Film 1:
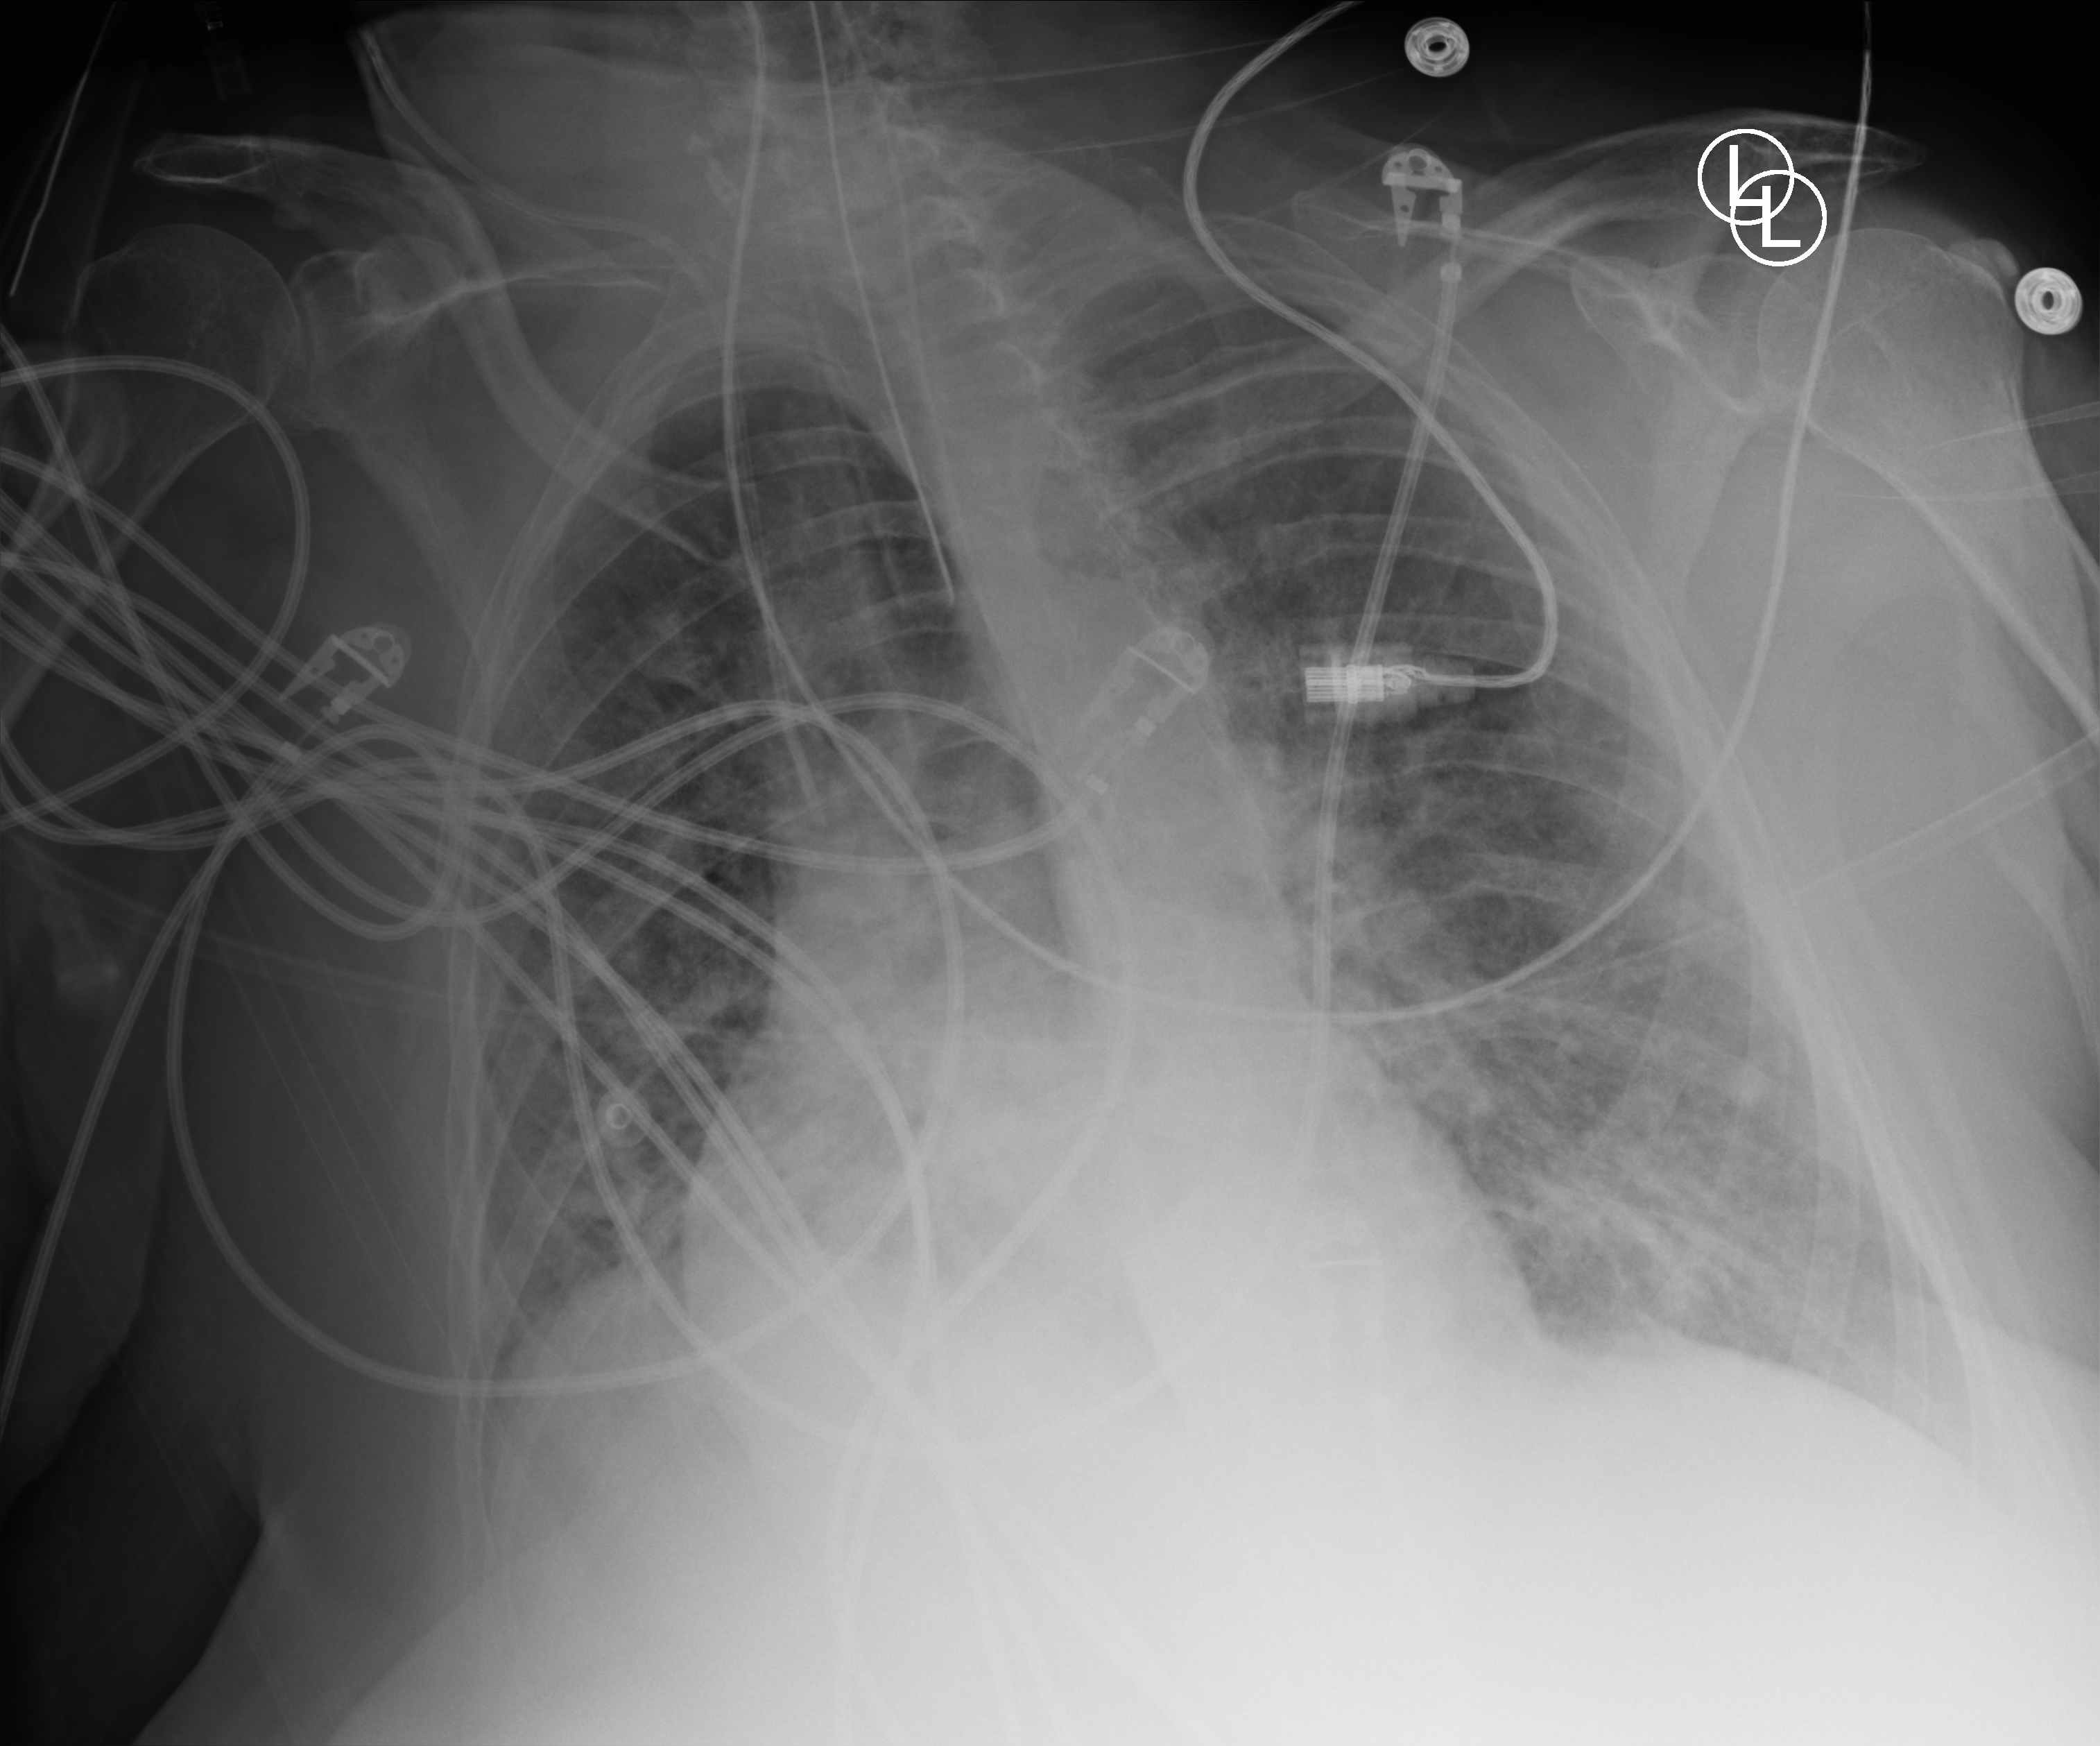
Chest X-ray, frontal view.
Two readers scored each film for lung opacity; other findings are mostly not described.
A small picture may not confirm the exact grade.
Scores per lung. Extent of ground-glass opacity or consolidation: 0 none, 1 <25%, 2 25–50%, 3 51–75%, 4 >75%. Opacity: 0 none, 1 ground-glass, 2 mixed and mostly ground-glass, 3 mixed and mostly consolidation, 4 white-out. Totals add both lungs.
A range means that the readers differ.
Right lung extent 3, opacity 1–2; left lung extent 3, opacity 1–2. Mean totals: extent 6 of 8, opacity 3 of 8.
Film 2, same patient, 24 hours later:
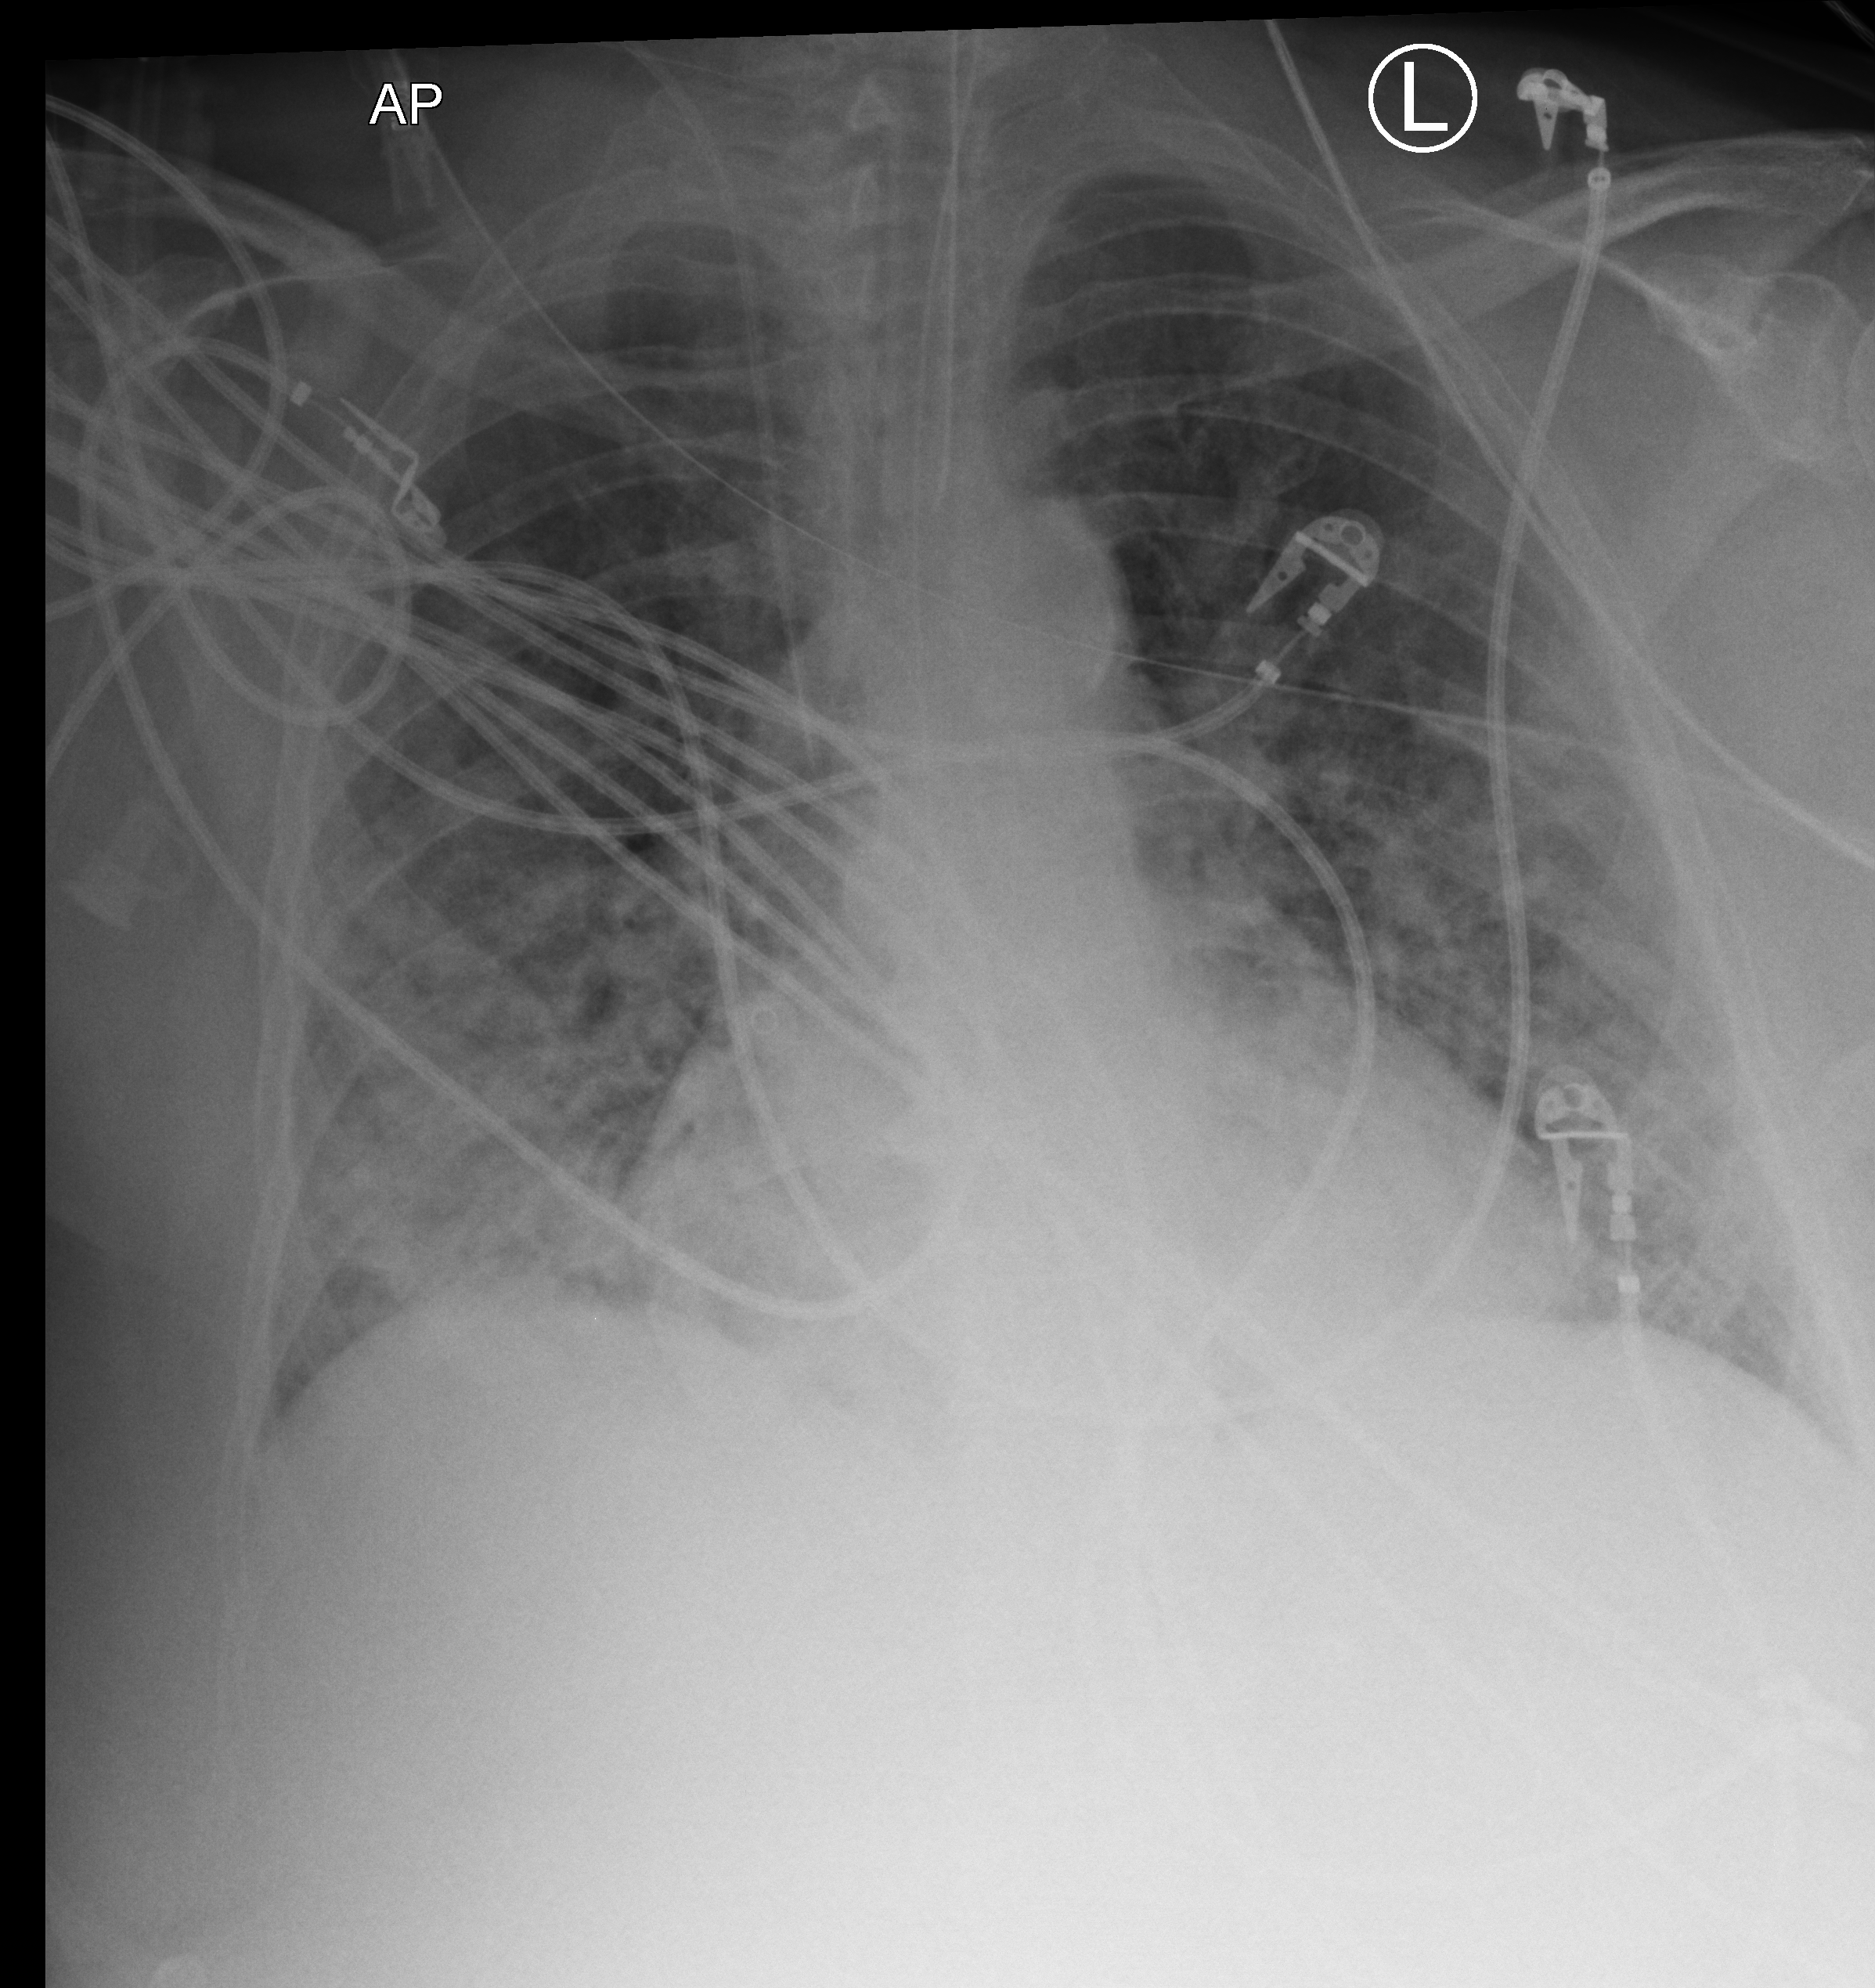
Right lung extent 3, opacity 1–2; left lung extent 3, opacity 1–2. Mean totals: extent 6 of 8, opacity 3 of 8.
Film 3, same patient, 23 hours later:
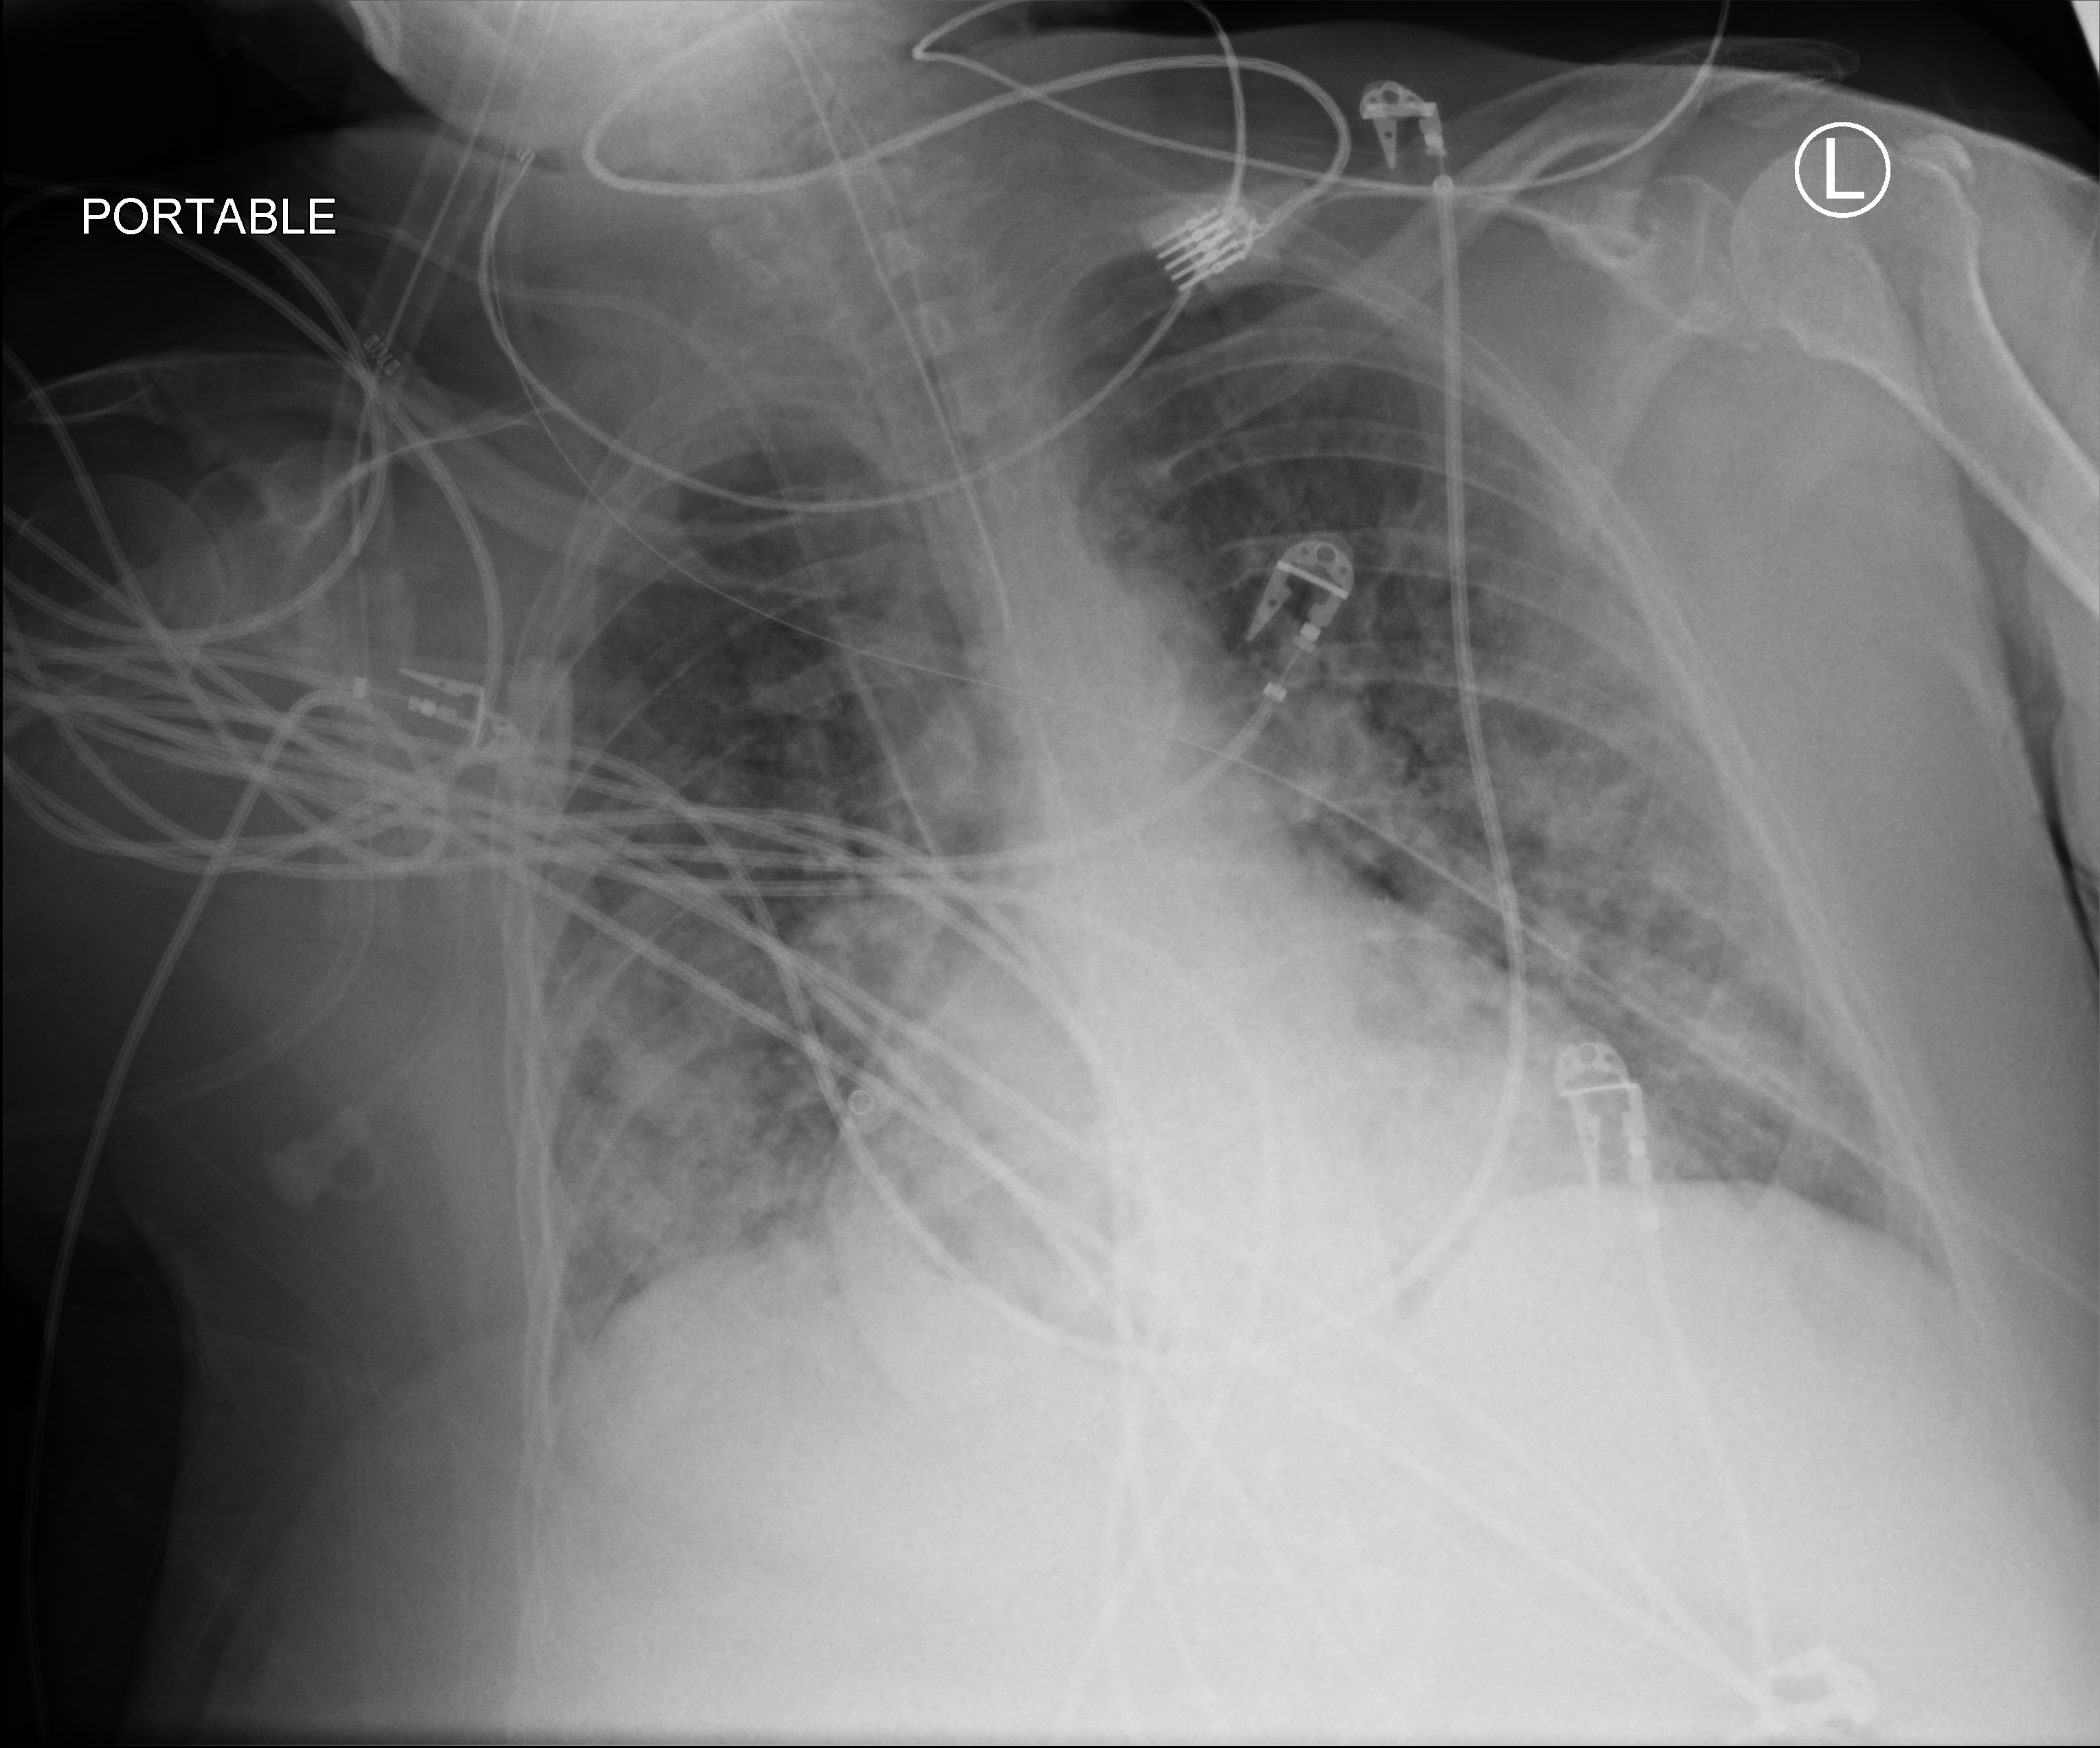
Right lung extent 3, opacity 1–2; left lung extent 3, opacity 1–2. Mean totals: extent 6 of 8, opacity 3 of 8.
Mean total extent is 6 of 8 on both the first and the last film.